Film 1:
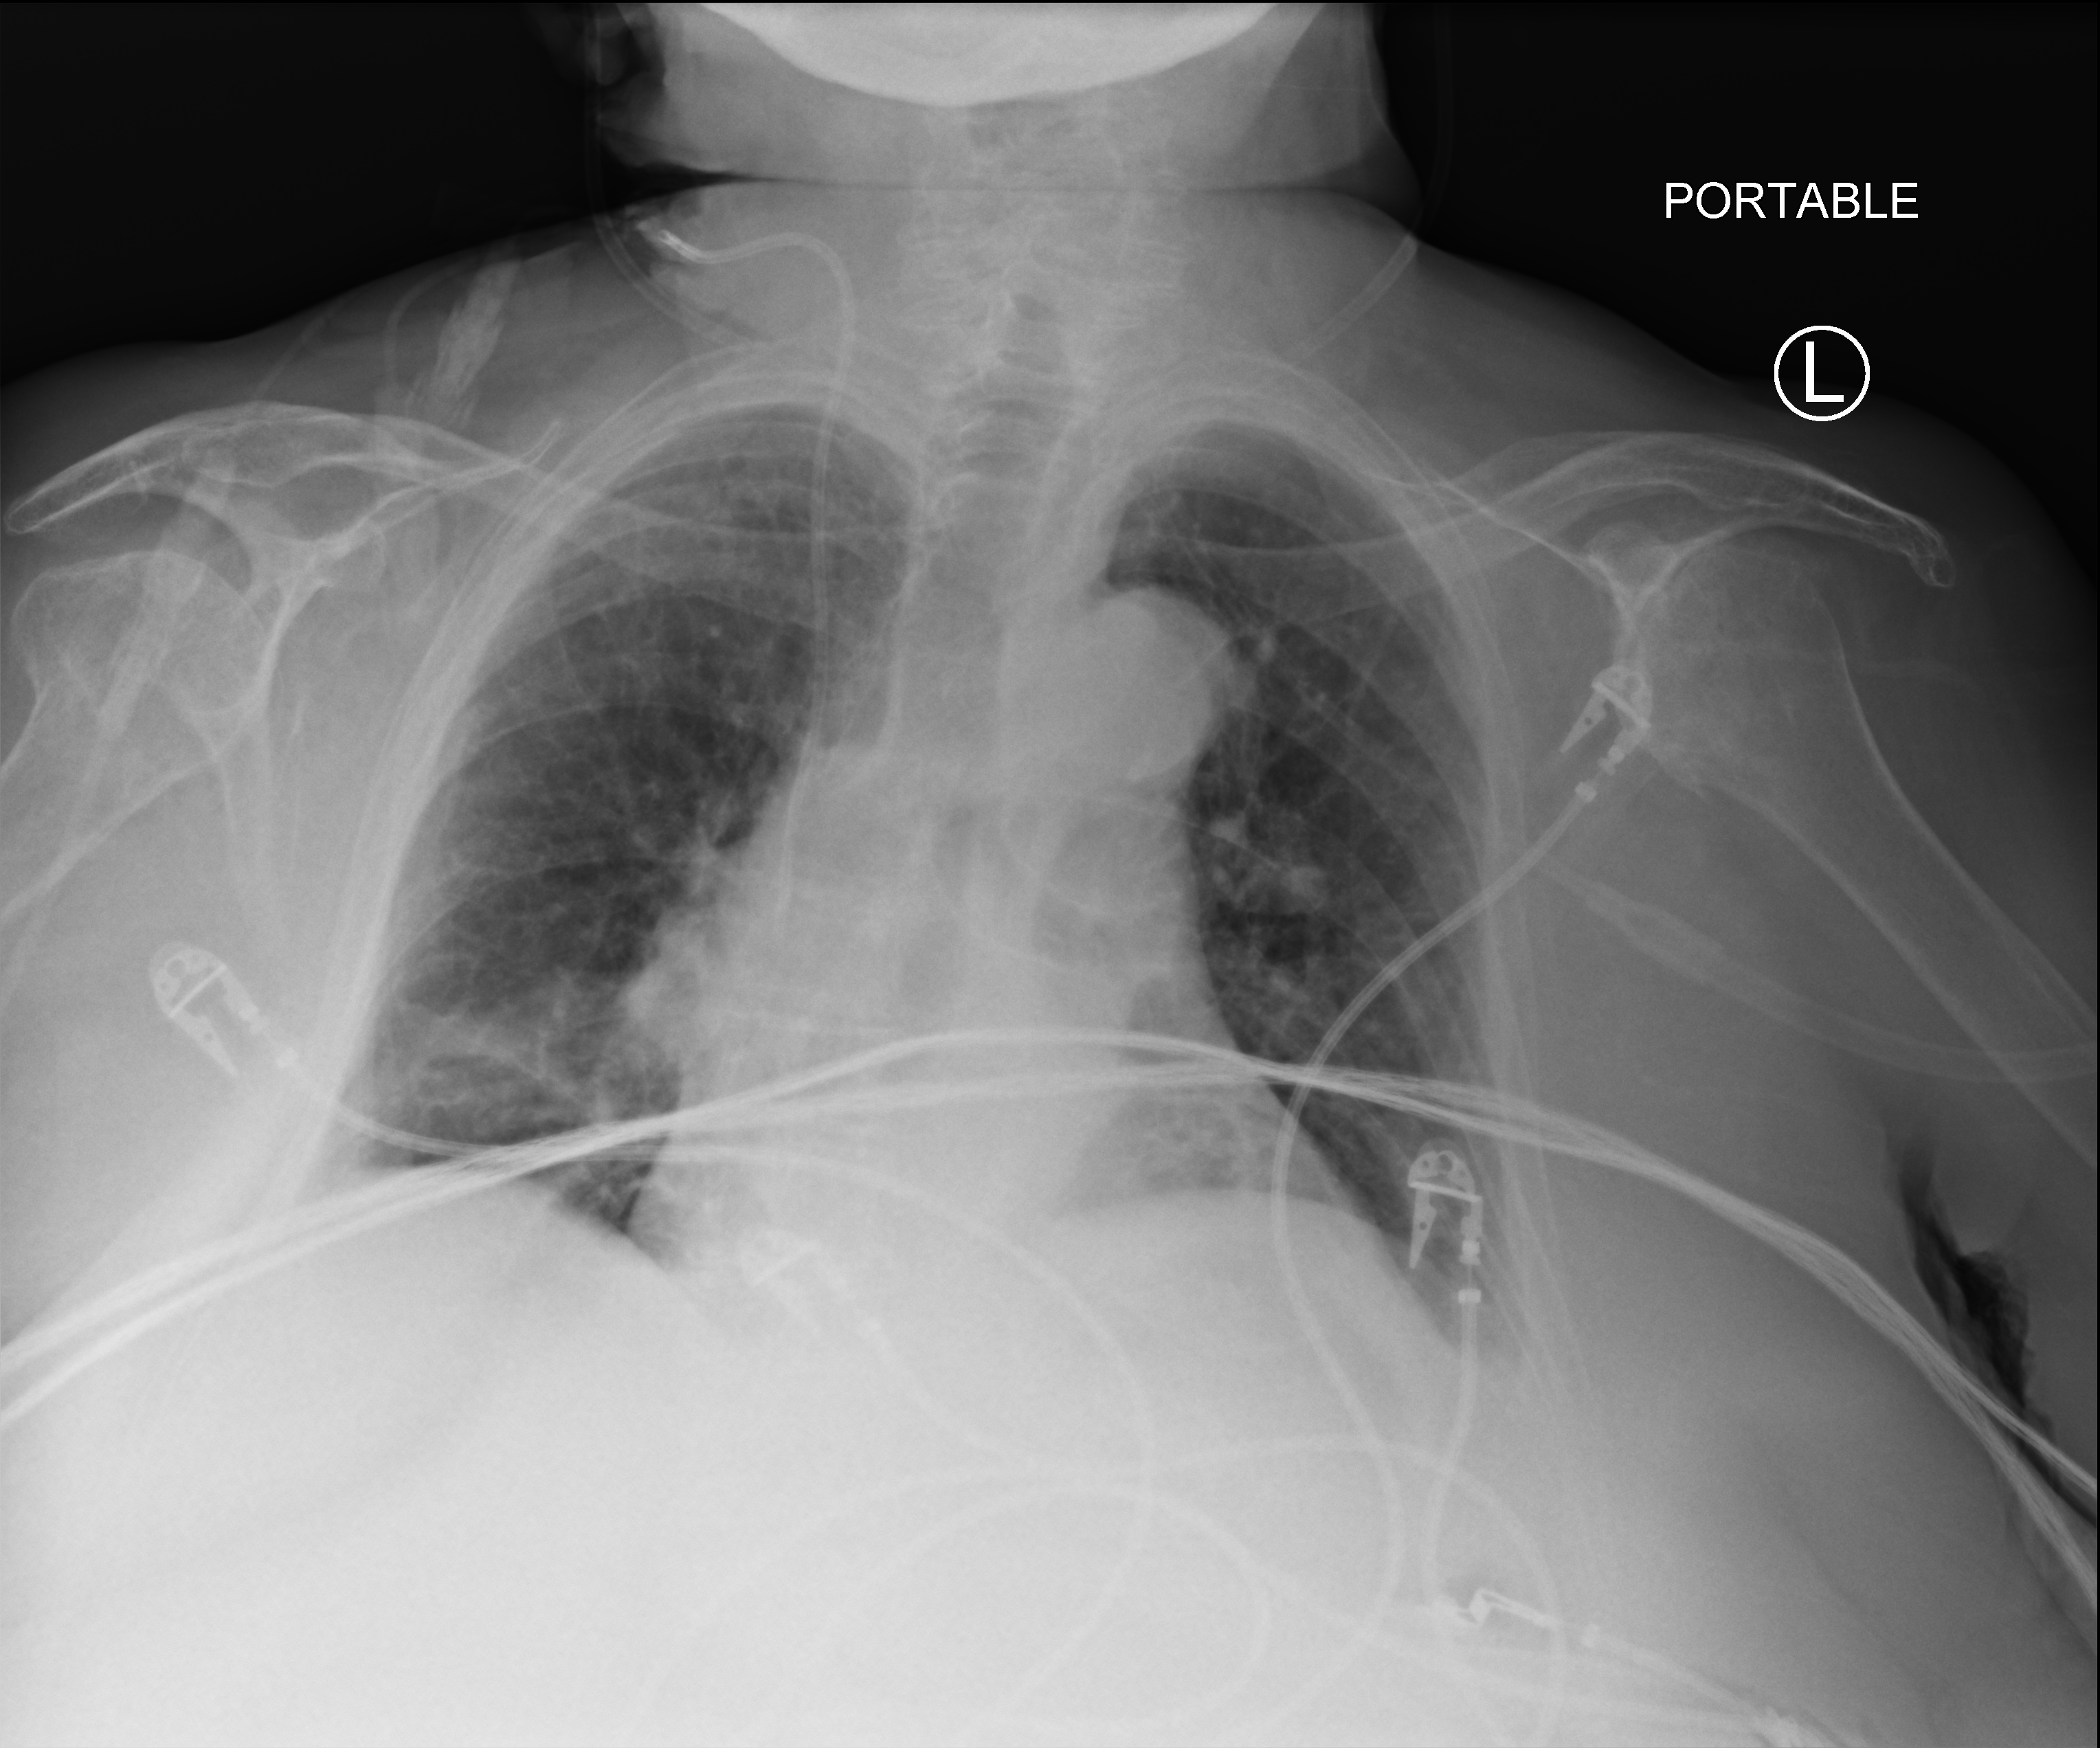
Chest X-ray, frontal view.
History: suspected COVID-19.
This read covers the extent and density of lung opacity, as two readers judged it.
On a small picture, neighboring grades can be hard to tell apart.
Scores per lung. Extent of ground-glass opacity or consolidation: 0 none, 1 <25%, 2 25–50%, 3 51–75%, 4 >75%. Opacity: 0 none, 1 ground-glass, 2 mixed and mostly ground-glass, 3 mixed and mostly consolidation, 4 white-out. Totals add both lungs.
Reader 1: extent right 1, left 1 (total 2); opacity right 1, left 1 (total 2).
Reader 2: extent right 2, left 1 (total 3); opacity right 3, left 1 (total 4).
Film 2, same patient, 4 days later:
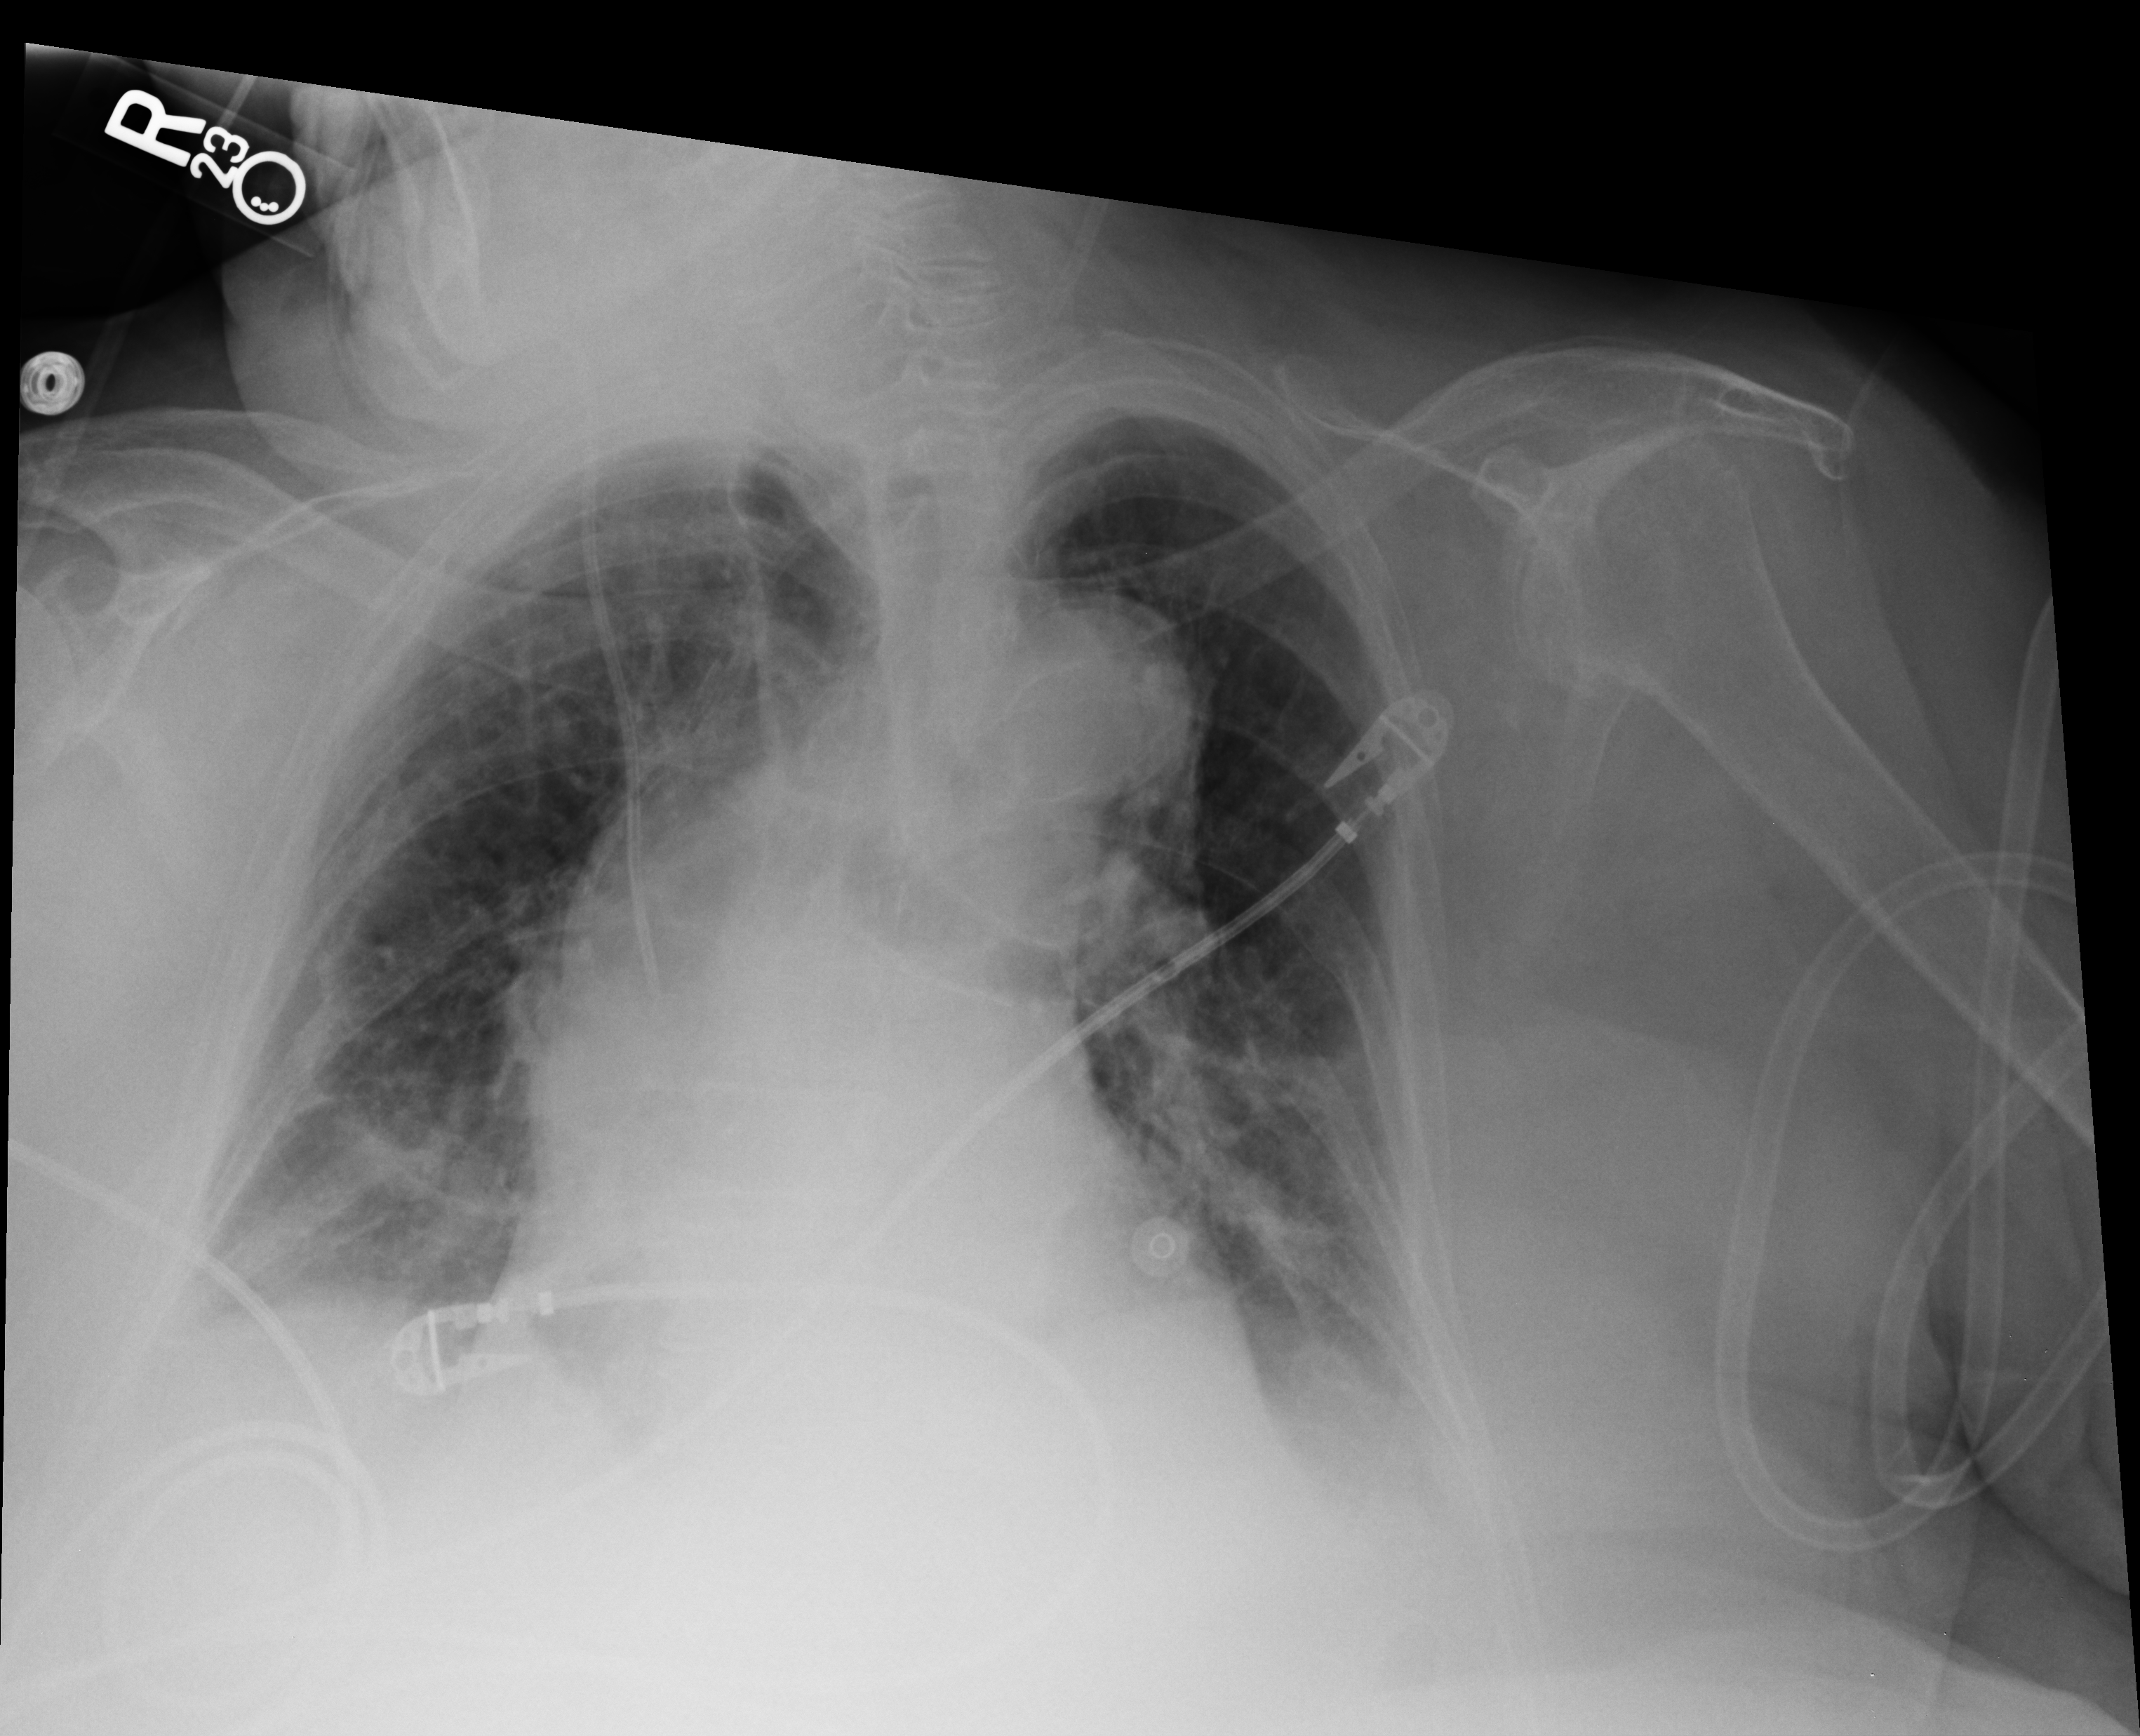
Reader 1: extent right 3, left 2 (total 5); opacity right 2, left 2 (total 4).
Reader 2: extent right 2, left 2 (total 4); opacity right 3, left 3 (total 6).
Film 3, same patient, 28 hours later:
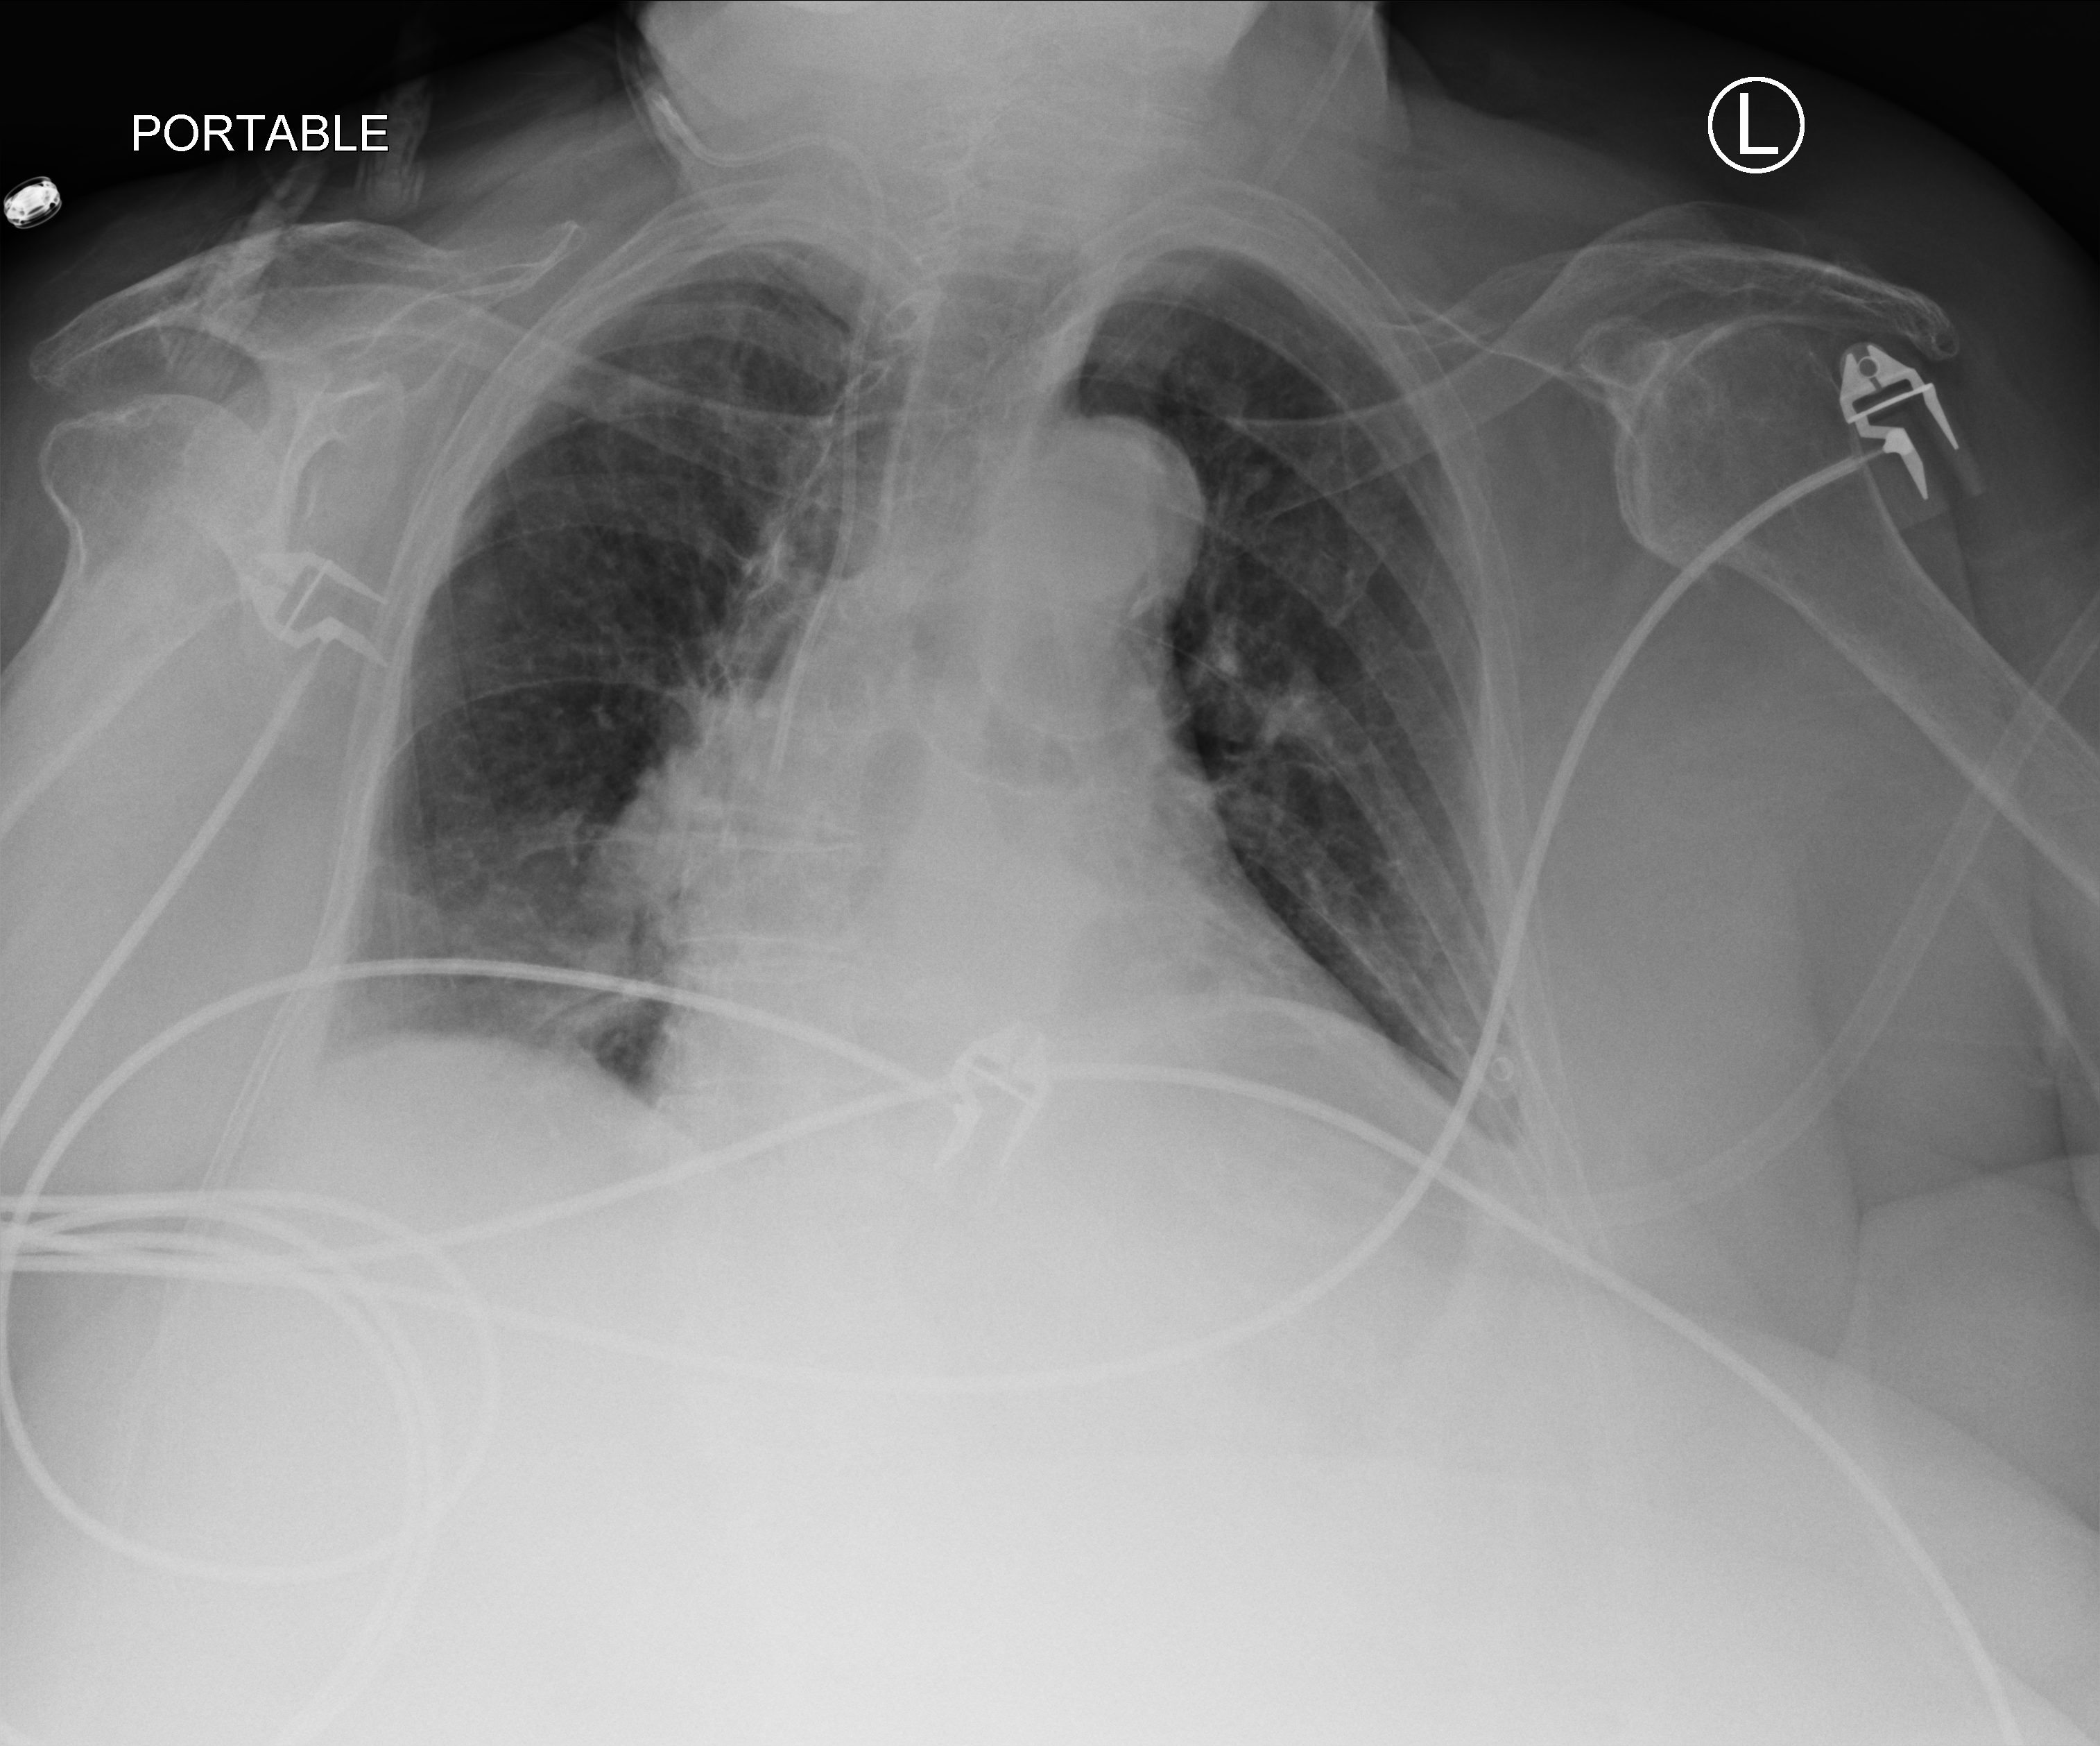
Reader 1: extent right 1, left 1 (total 2); opacity right 1, left 1 (total 2).
Reader 2: extent right 2, left 1 (total 3); opacity right 3, left 1 (total 4).
Mean total extent is 2.5 of 8 on both the first and the last film.